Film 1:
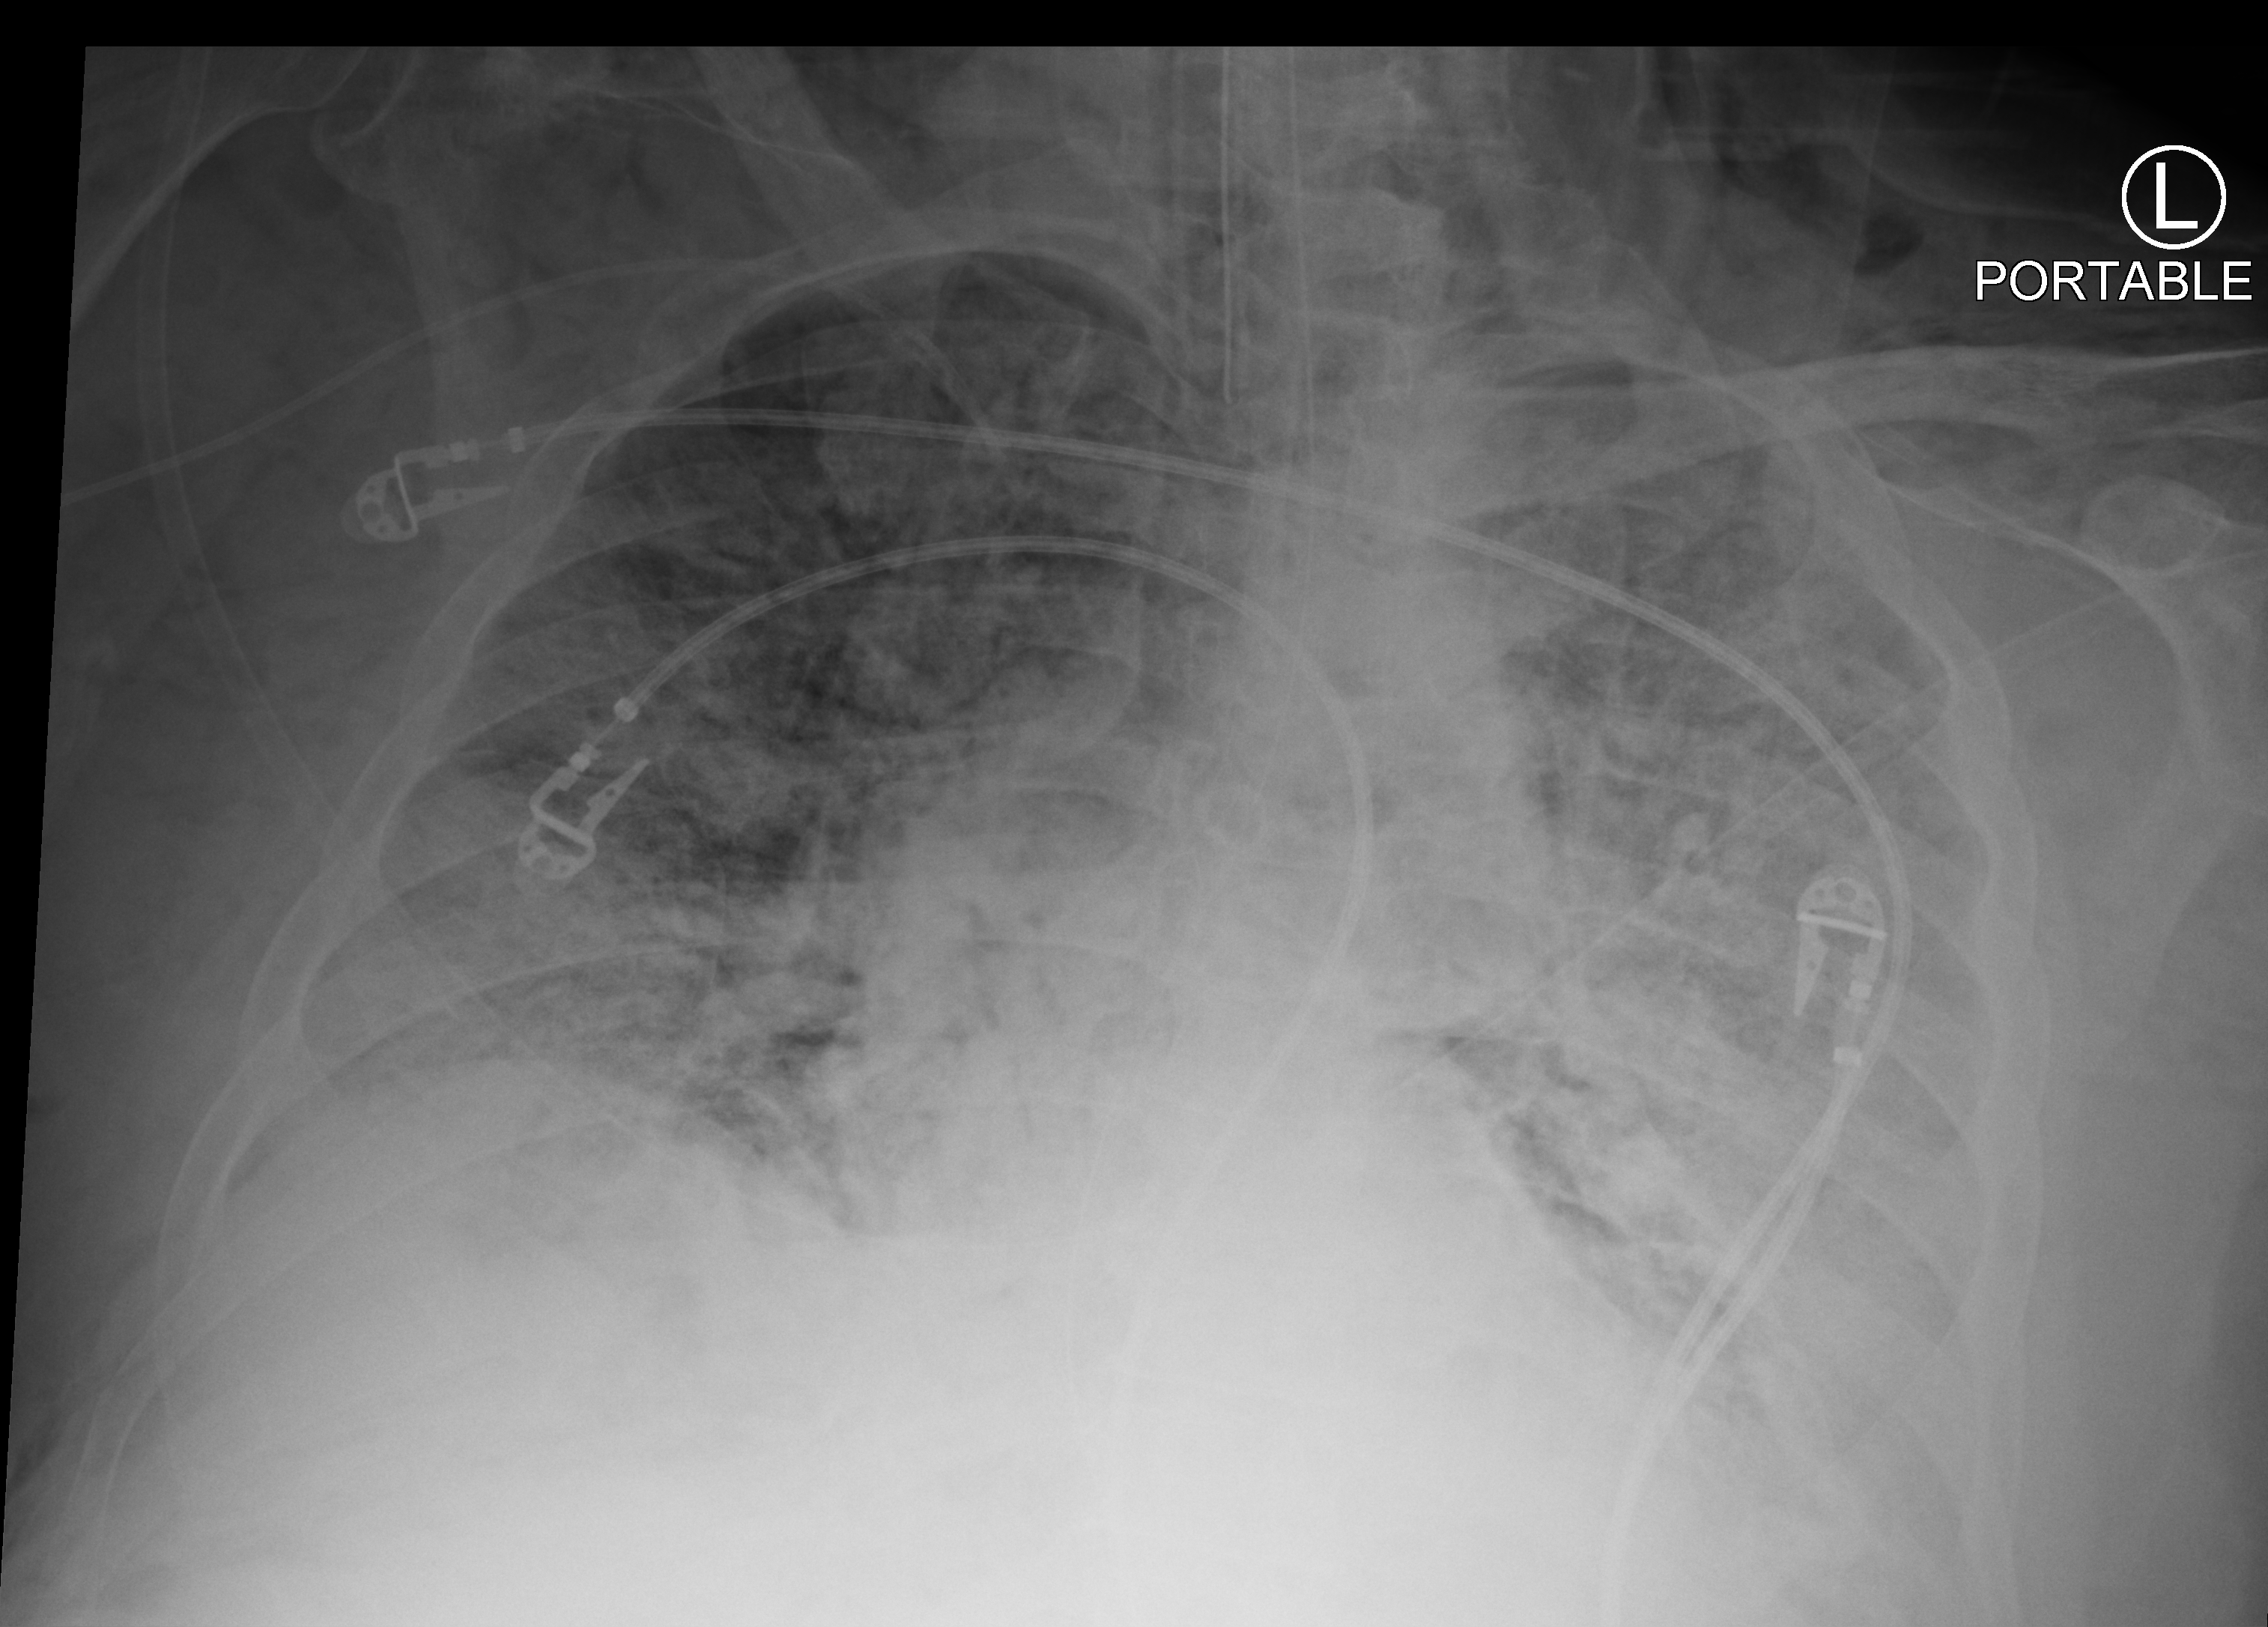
Frontal chest film.
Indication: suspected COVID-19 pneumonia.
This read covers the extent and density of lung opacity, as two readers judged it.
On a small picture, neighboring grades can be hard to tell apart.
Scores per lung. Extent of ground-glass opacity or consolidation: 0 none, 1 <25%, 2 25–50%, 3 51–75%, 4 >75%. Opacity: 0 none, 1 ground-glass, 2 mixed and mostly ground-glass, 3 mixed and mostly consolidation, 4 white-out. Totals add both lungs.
Reader 1: extent right 4, left 4 (total 8); opacity right 4, left 4 (total 8).
Reader 2: extent right 4, left 4 (total 8); opacity right 3, left 4 (total 7).
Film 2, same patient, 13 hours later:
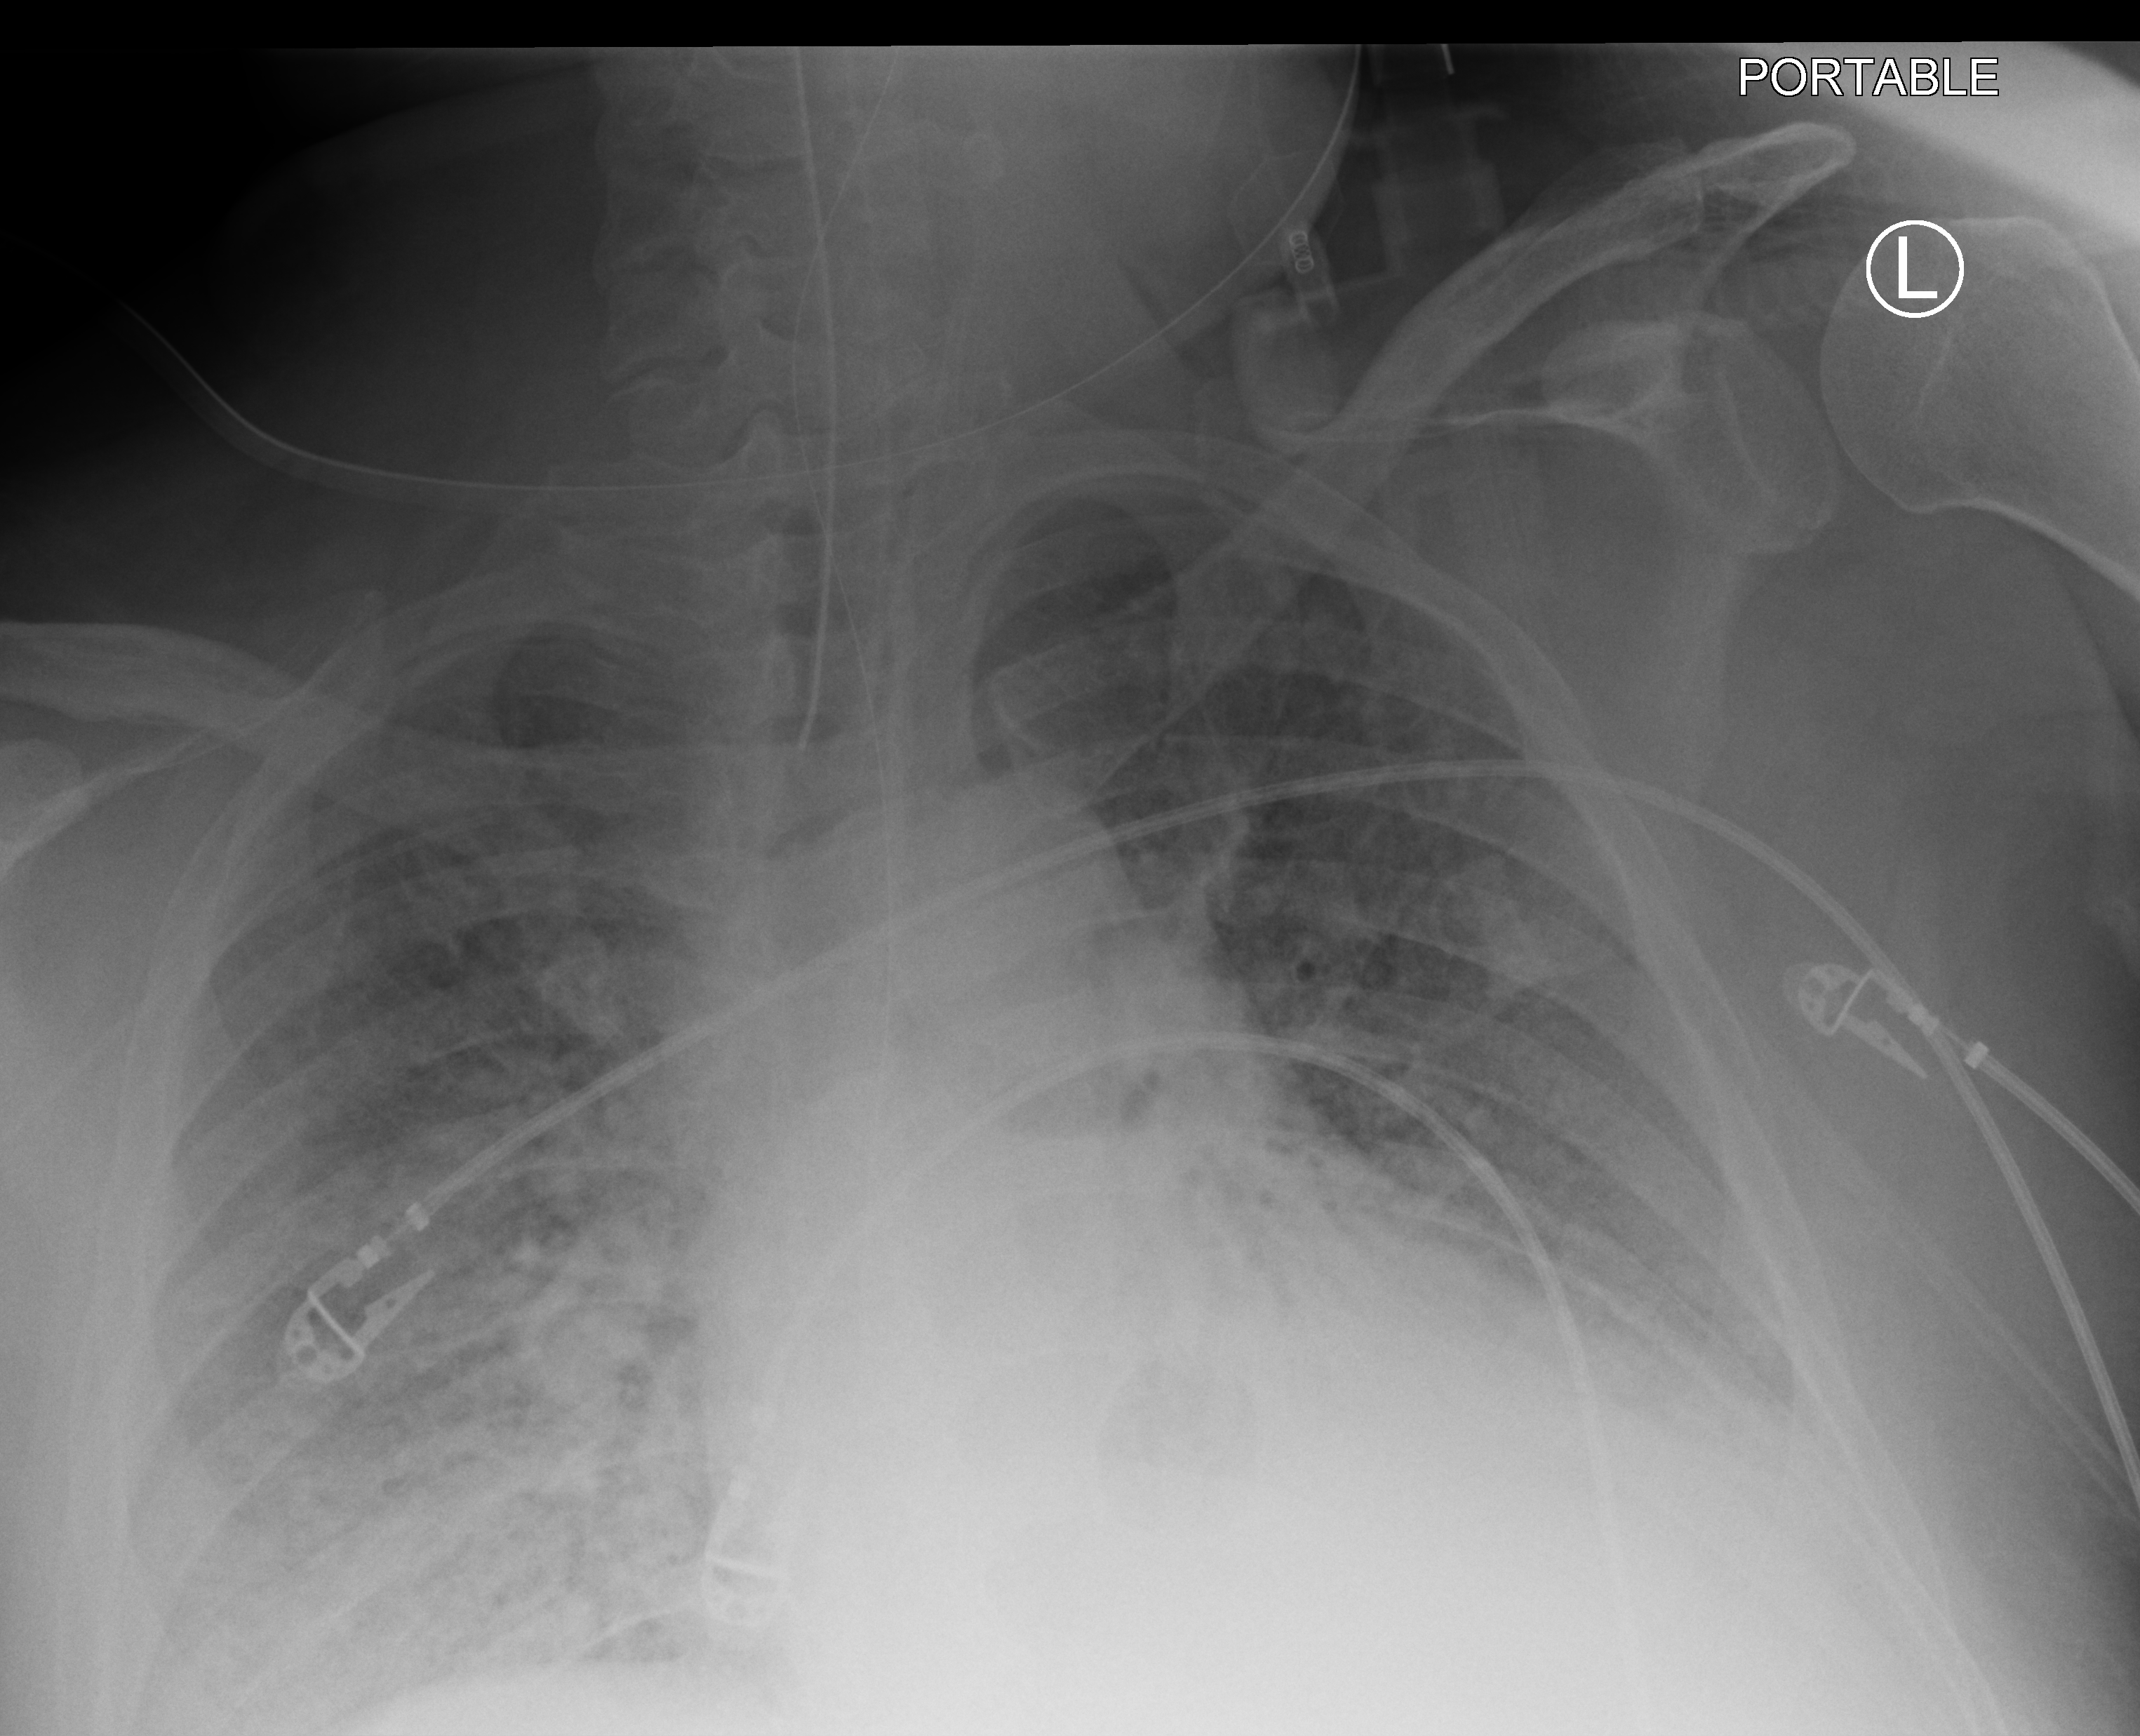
Reader 1: extent right 4, left 4 (total 8); opacity right 3, left 3 (total 6).
Reader 2: extent right 4, left 3 (total 7); opacity right 3, left 3 (total 6).
From the first film to the last, mean total extent fell from 8 to 7.5 of 8.